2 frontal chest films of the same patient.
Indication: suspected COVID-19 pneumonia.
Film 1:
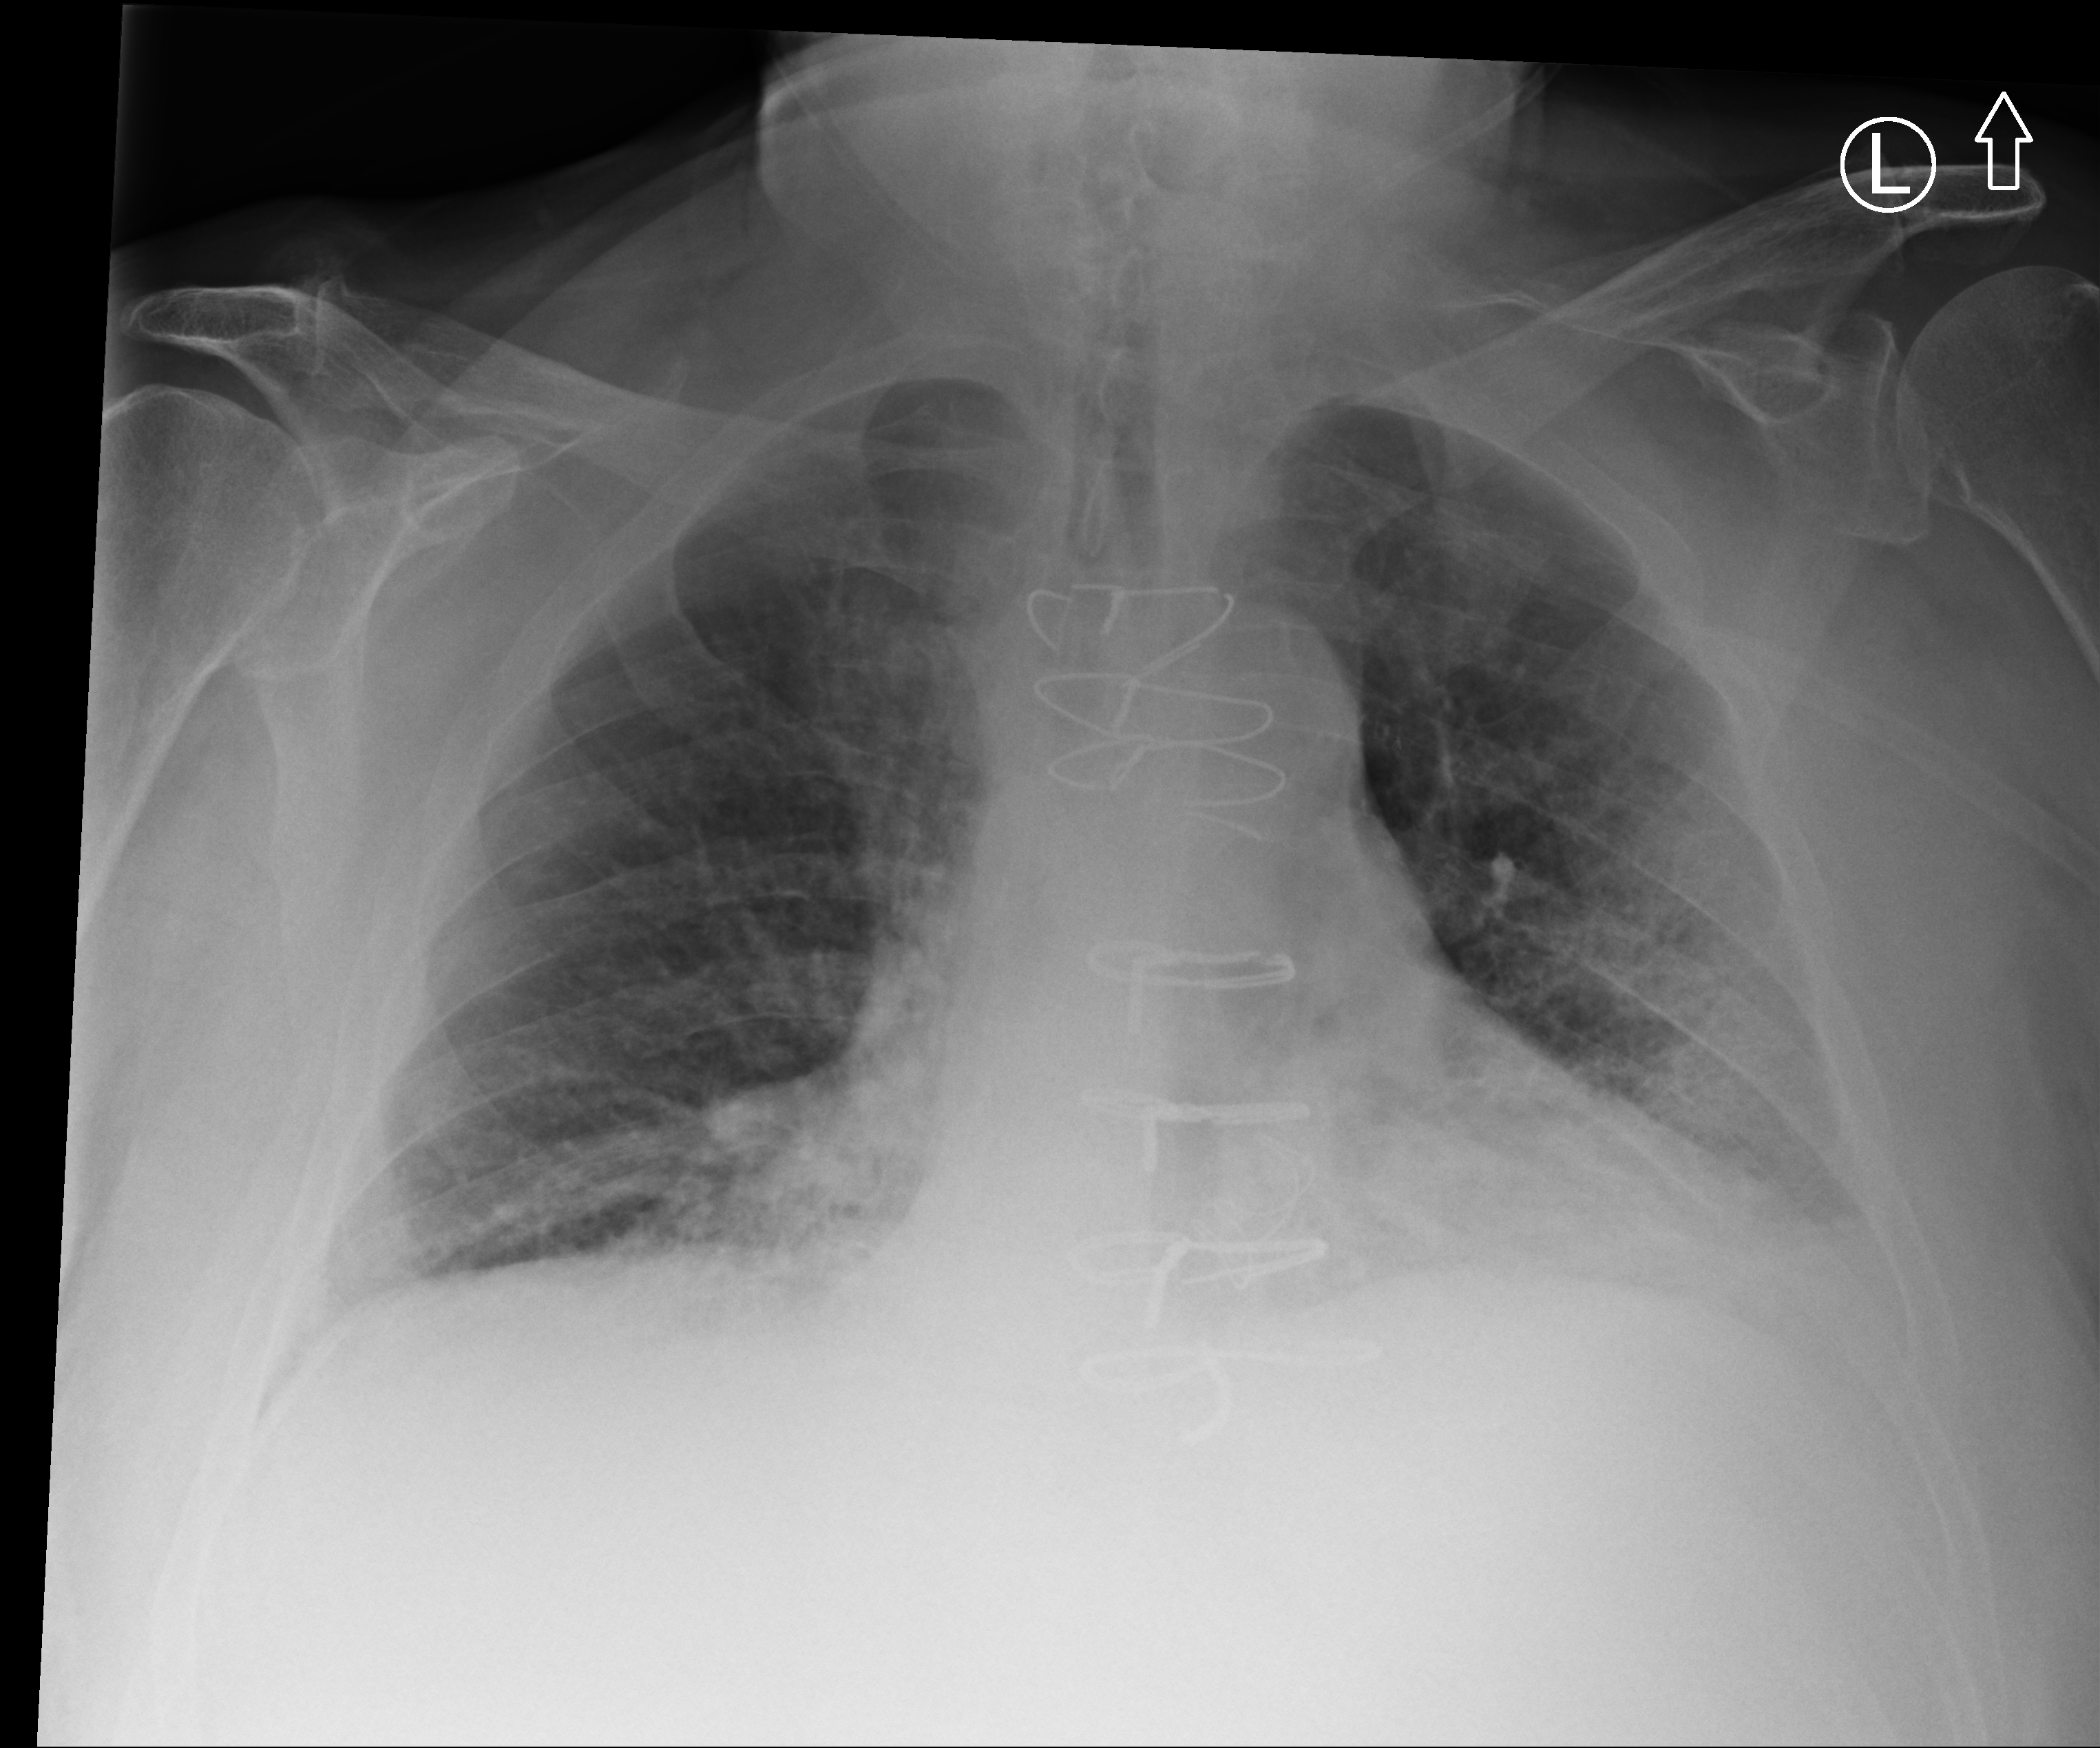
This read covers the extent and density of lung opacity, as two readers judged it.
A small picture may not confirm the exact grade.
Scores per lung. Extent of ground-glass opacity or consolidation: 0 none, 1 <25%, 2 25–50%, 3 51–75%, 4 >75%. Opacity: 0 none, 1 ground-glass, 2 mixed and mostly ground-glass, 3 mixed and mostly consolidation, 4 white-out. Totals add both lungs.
Reader 1: extent right 1, left 2 (total 3); opacity right 1, left 2 (total 3).
Reader 2: extent right 1, left 2 (total 3); opacity right 1, left 1 (total 2).
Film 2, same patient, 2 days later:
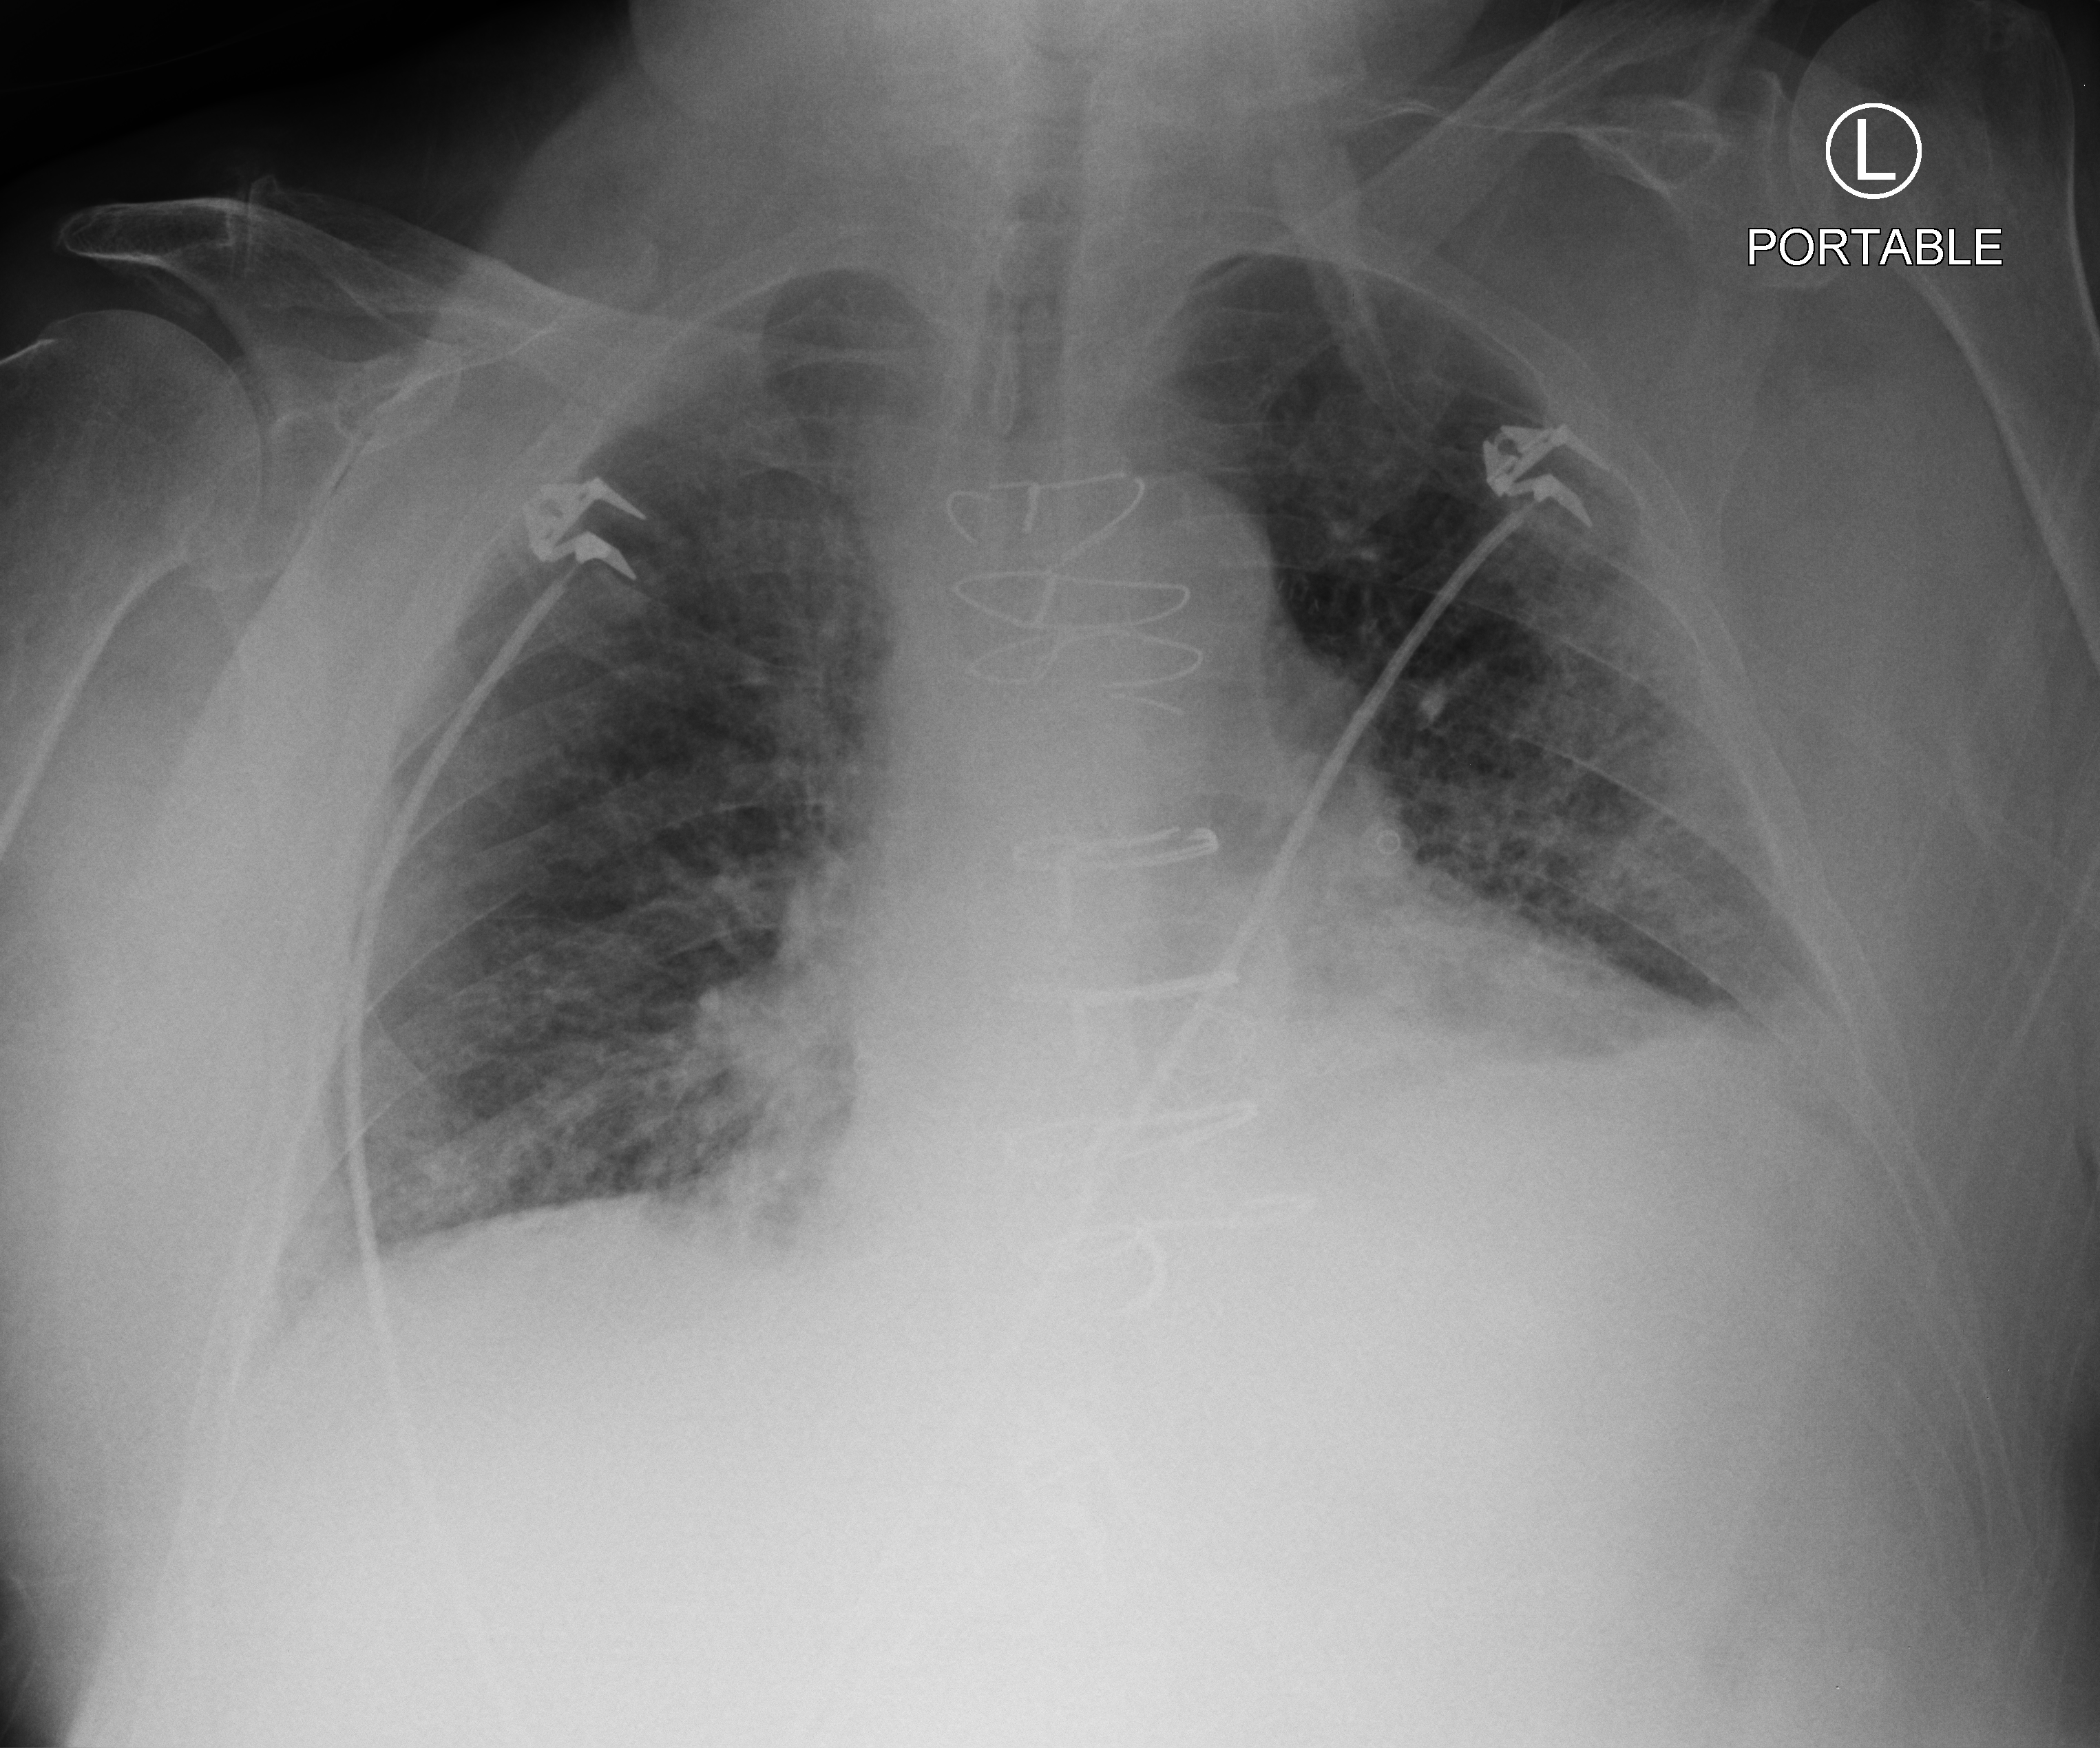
Reader 1: extent right 1, left 2 (total 3); opacity right 1, left 2 (total 3).
Reader 2: extent right 1, left 2 (total 3); opacity right 1, left 1 (total 2).
The first and last films have the same mean total extent, 3 of 8.